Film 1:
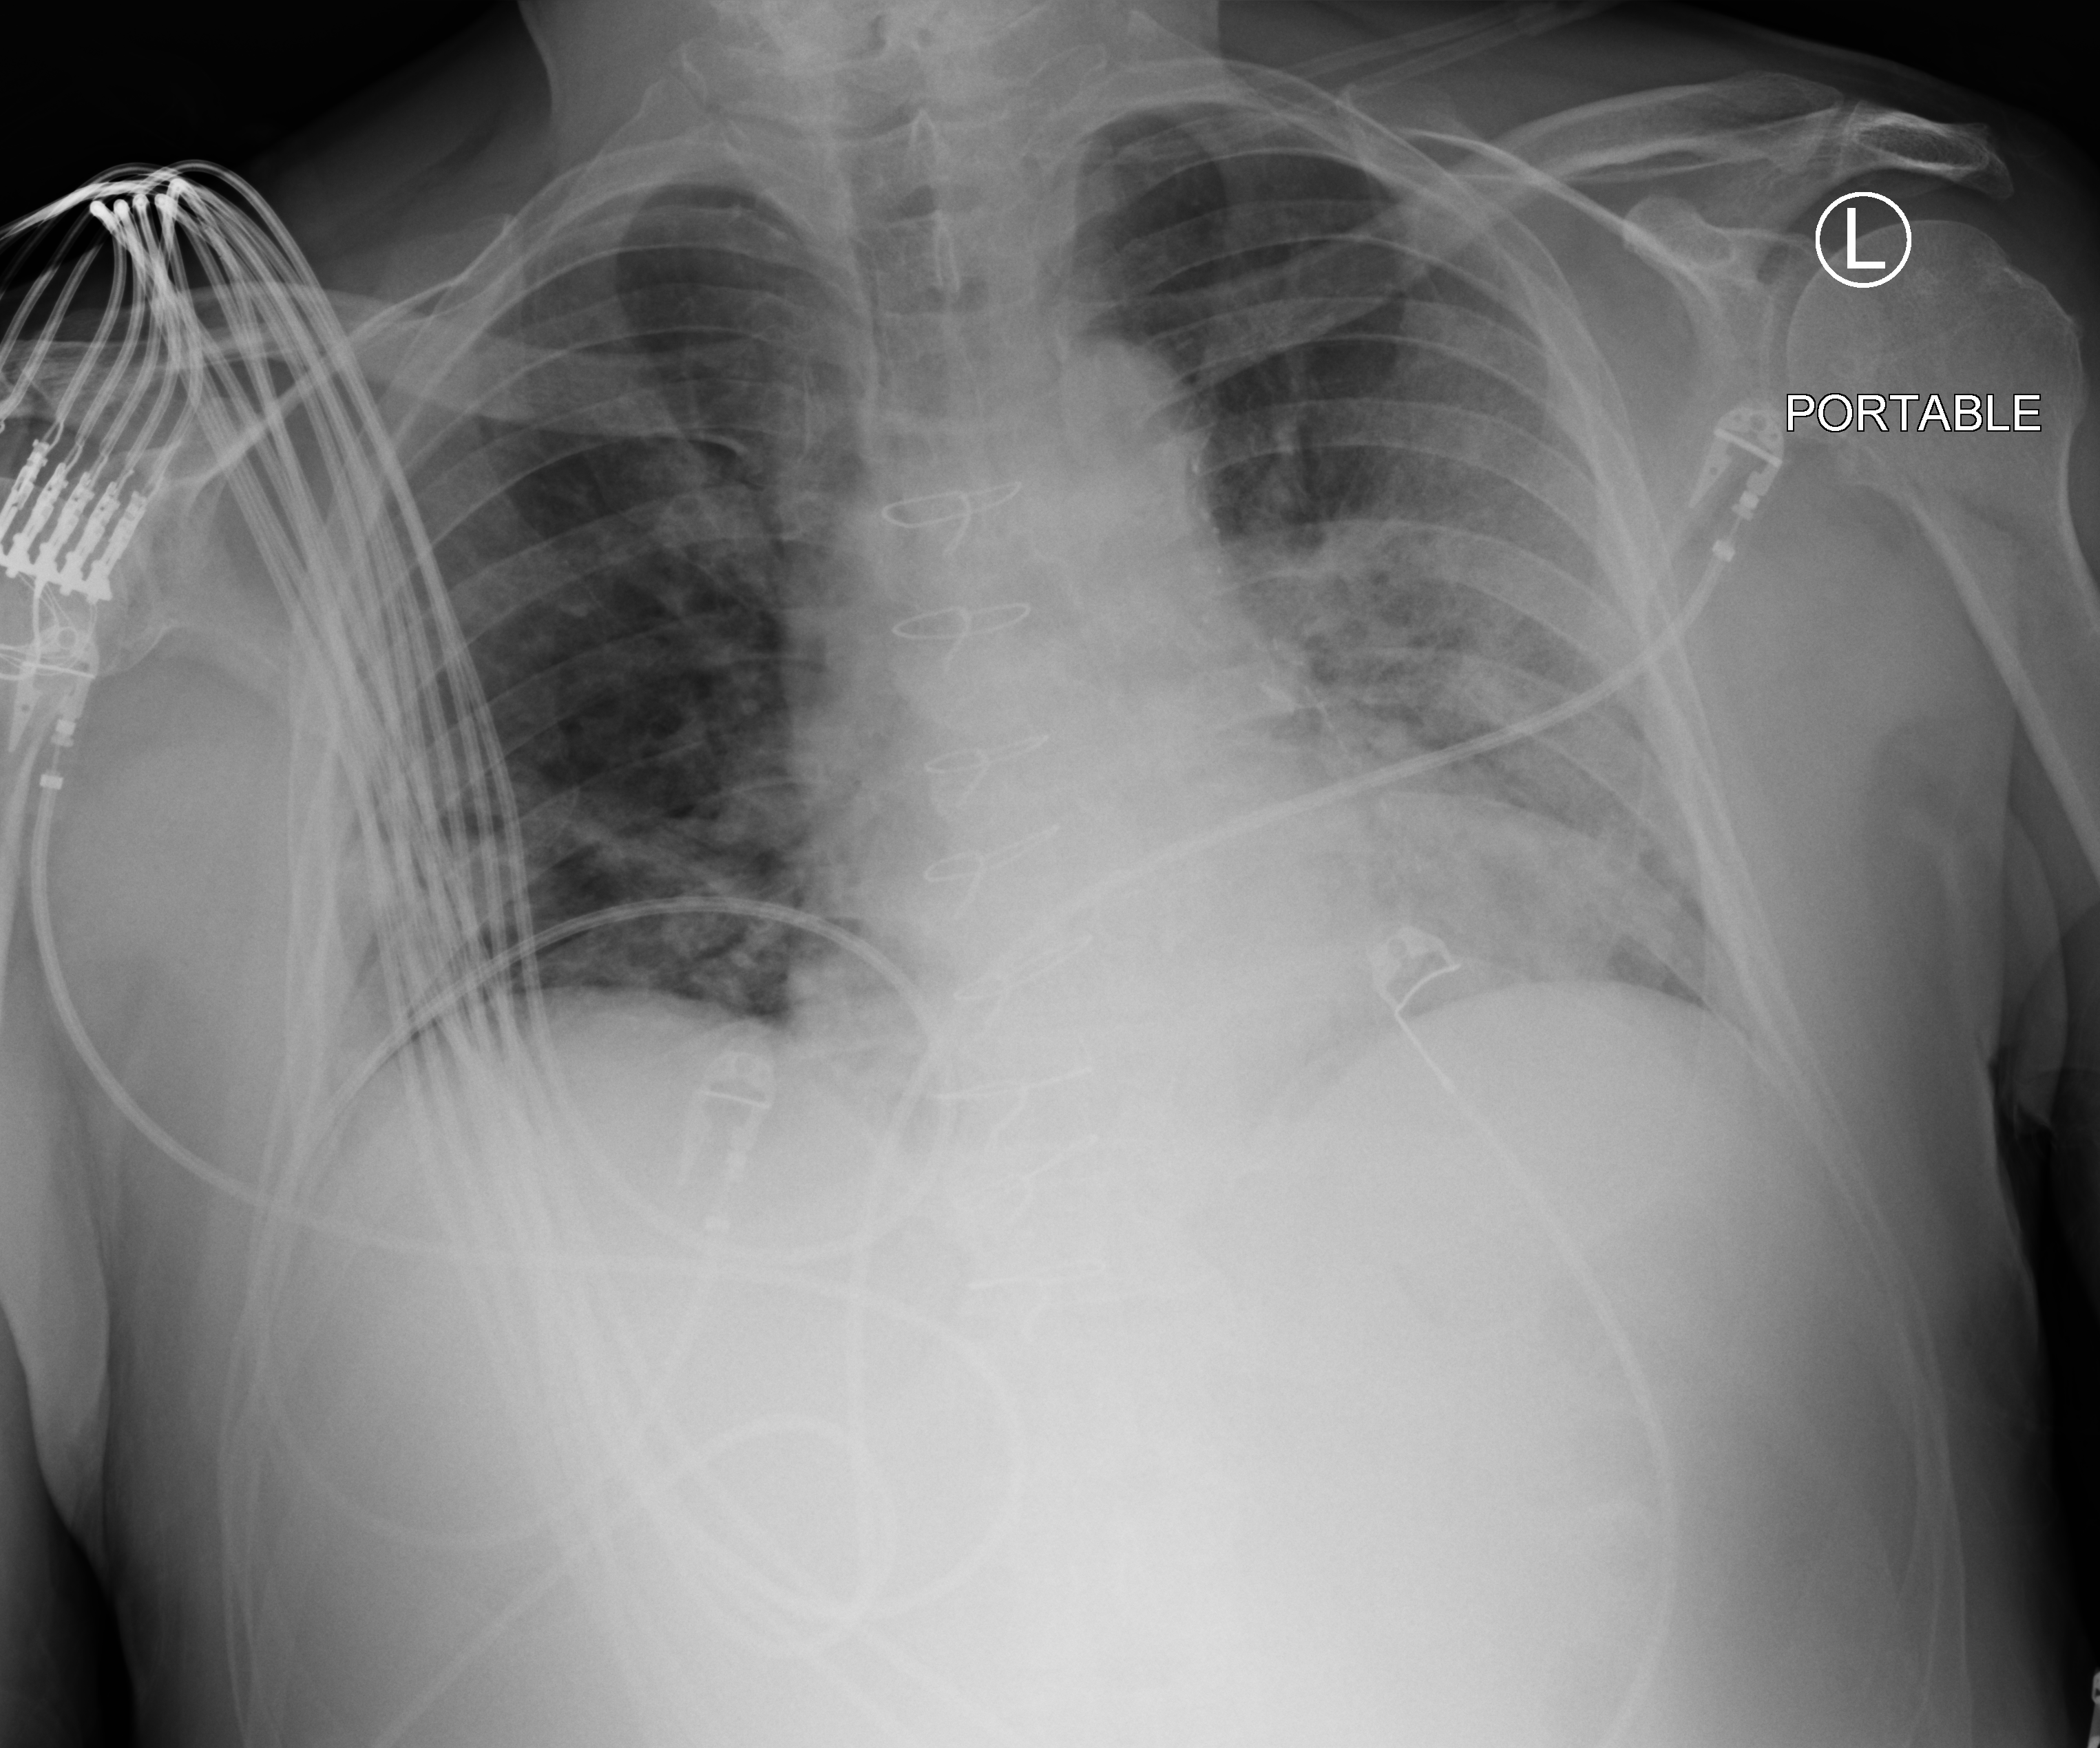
Frontal chest film.
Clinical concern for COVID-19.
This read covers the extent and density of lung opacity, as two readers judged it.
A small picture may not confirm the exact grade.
Right lung: one reader saw ground-glass opacity, involving under 25%; the other saw mixed opacity, mostly ground-glass, involving under 25%. Left lung: one reader saw ground-glass opacity, involving 51–75%; the other saw mixed opacity, mostly ground-glass, involving over 75%.
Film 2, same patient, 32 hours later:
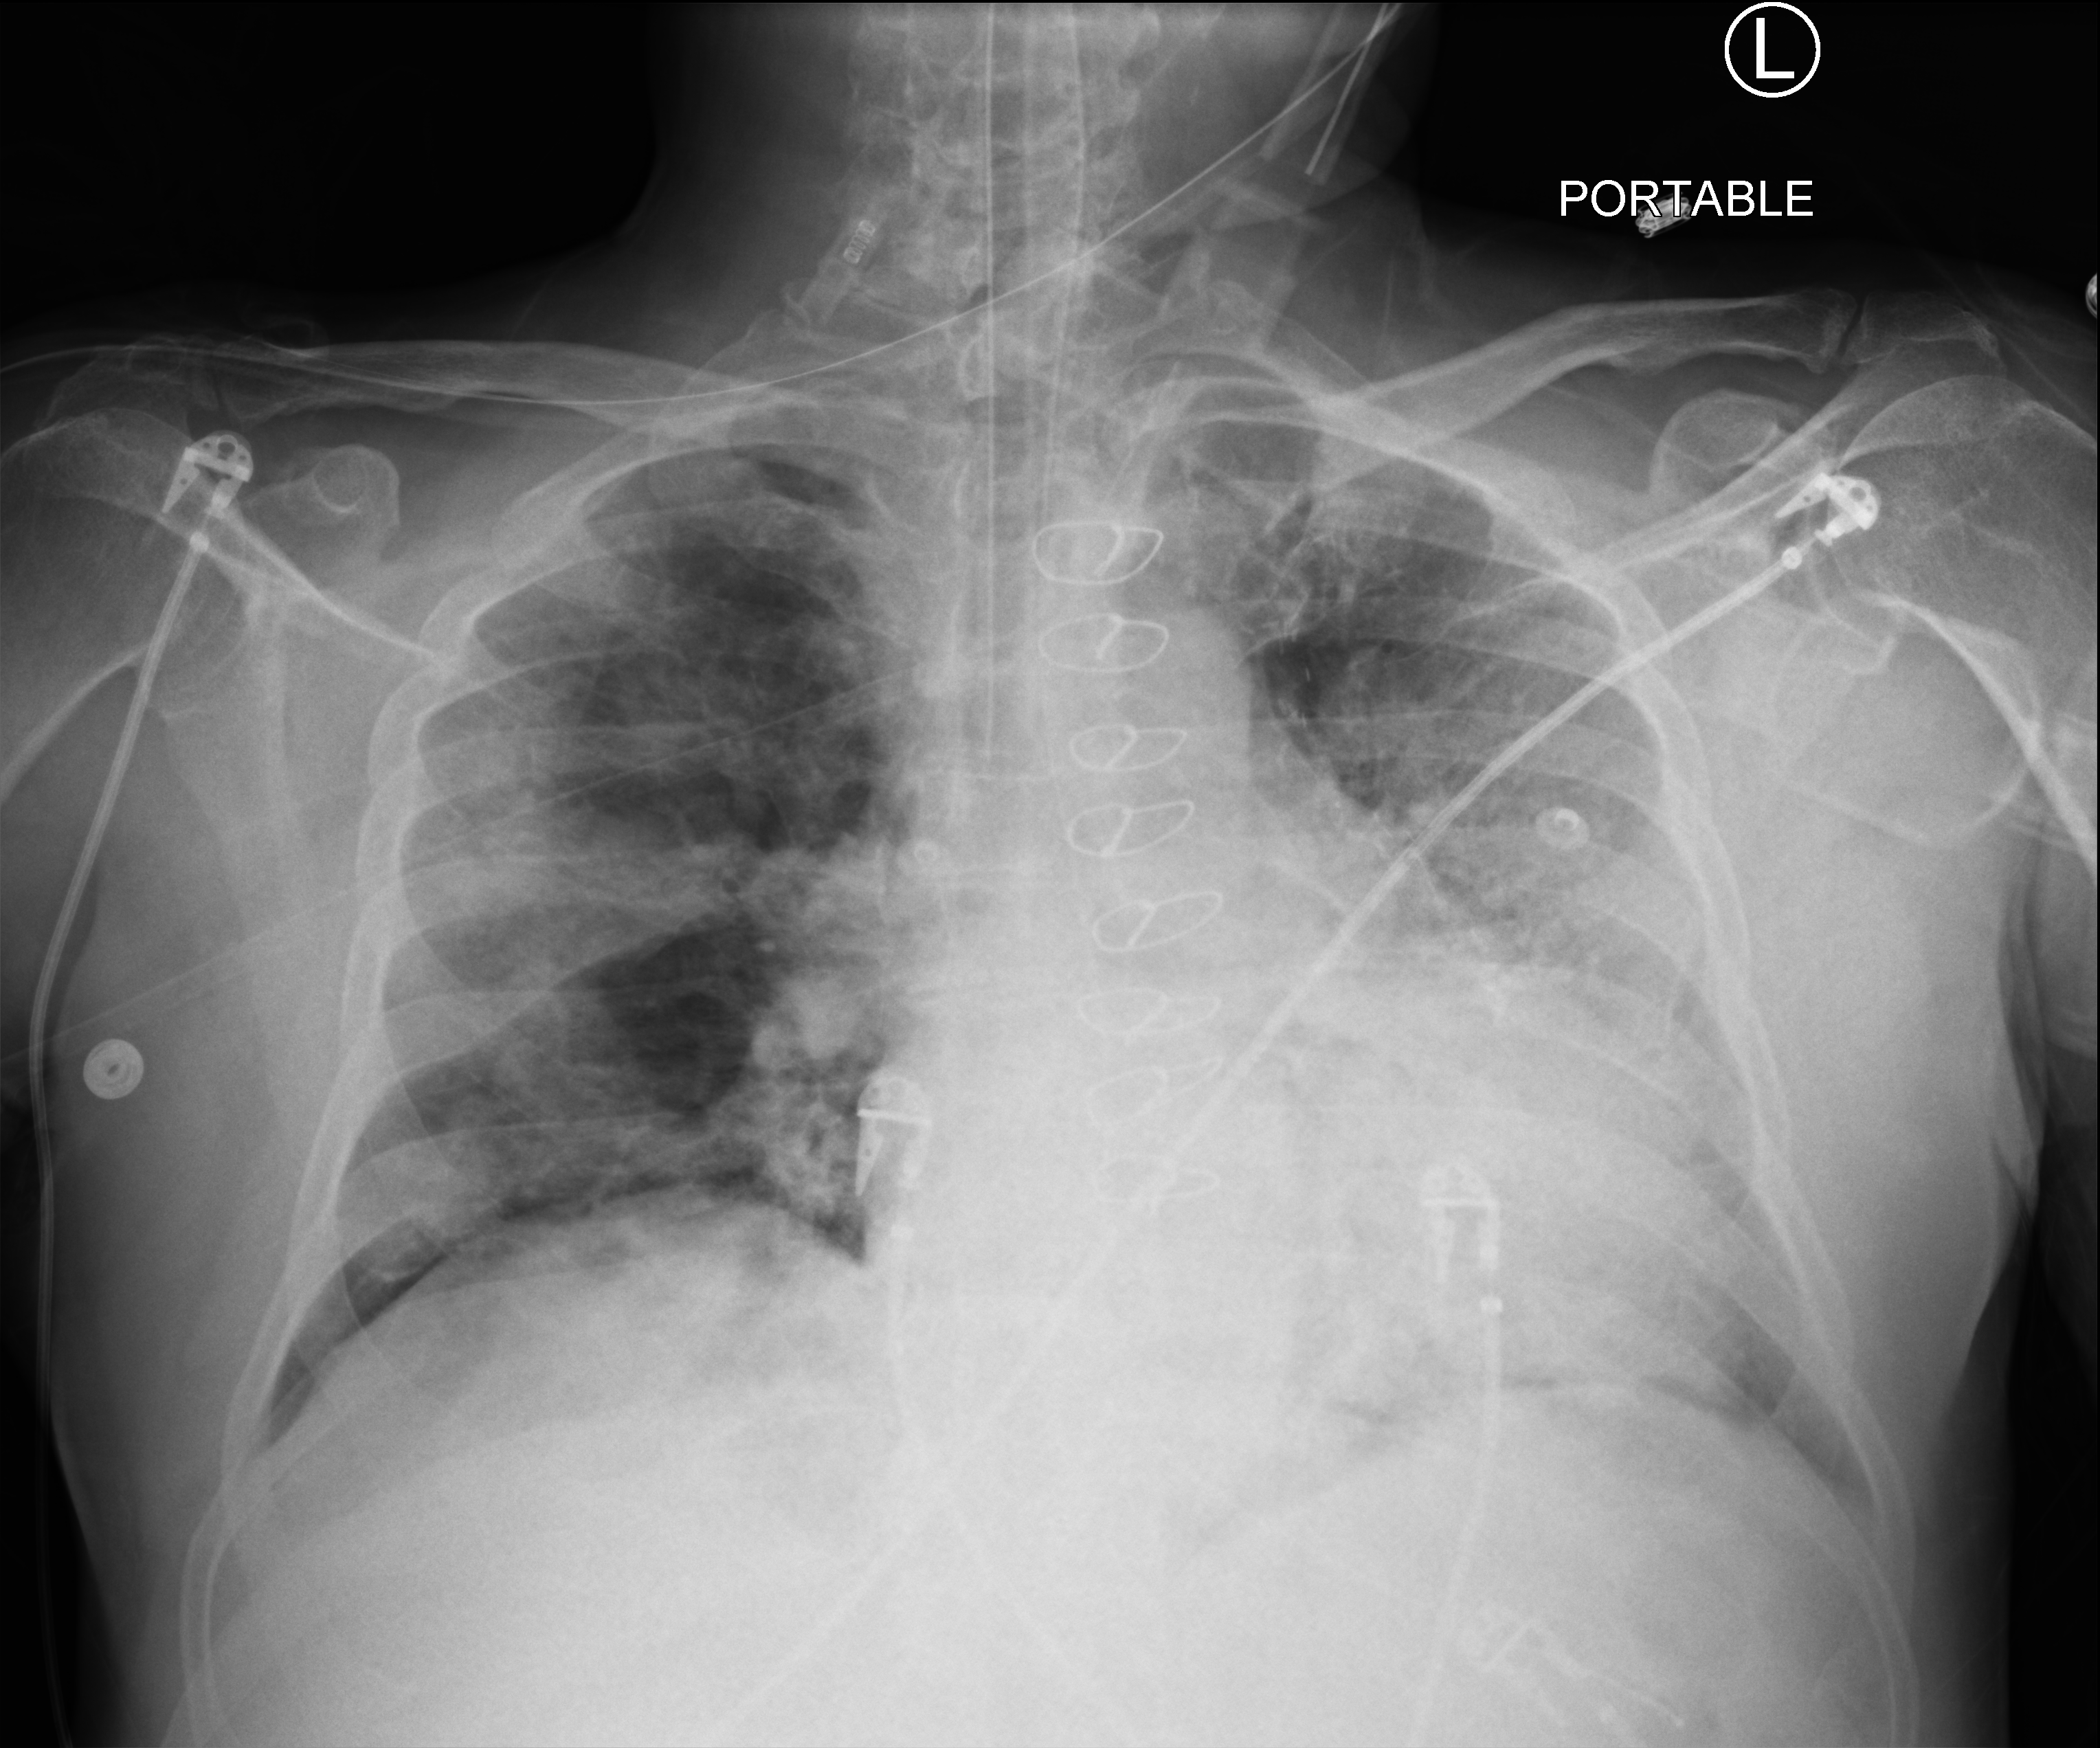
Right lung: mixed opacity, mostly ground-glass, involving 51–100% (readers differ). Left lung: mixed opacity, mostly consolidation, involving 51–100% (readers differ).
From the first film to the last, mean total extent rose from 4.5 to 7 of 8.